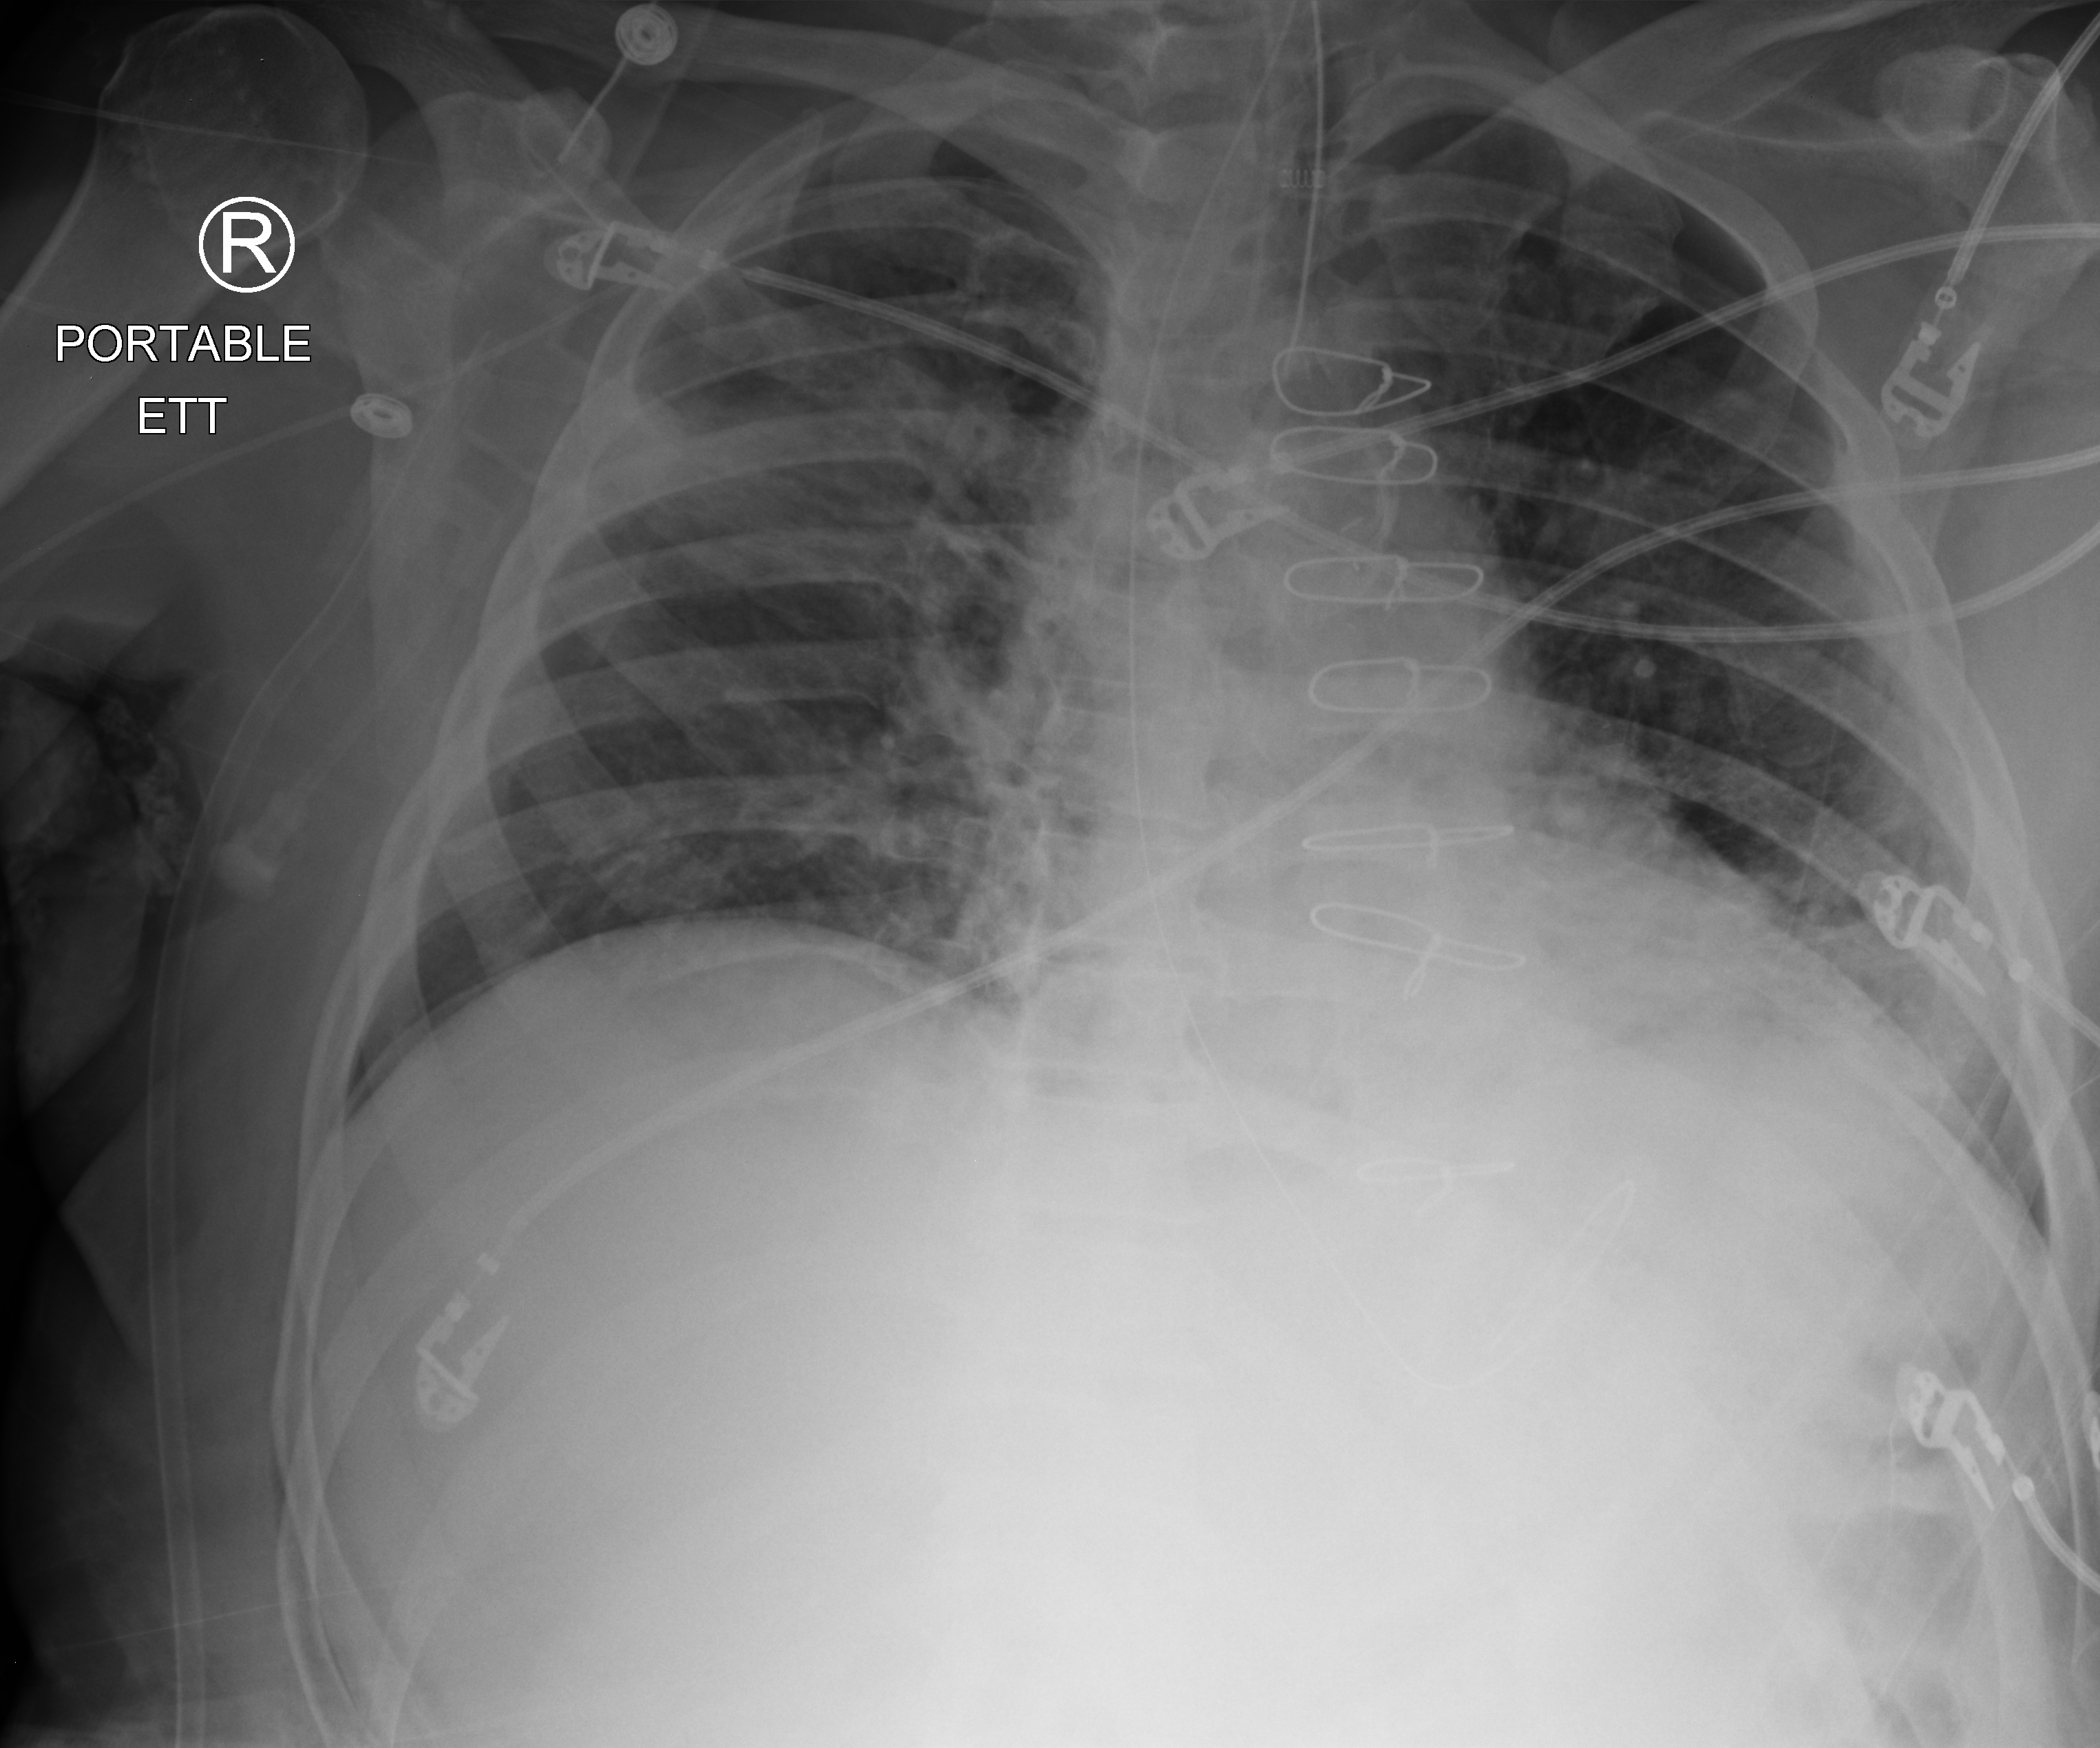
Chest X-ray, frontal view.
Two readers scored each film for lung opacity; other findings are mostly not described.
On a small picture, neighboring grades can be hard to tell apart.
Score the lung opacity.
Right lung: one reader saw ground-glass opacity, involving 25–50%; the other saw mixed opacity, mostly ground-glass, involving 51–75%. Left lung: one reader saw ground-glass opacity, involving under 25%; the other saw mixed opacity, mostly ground-glass, involving 25–50%.